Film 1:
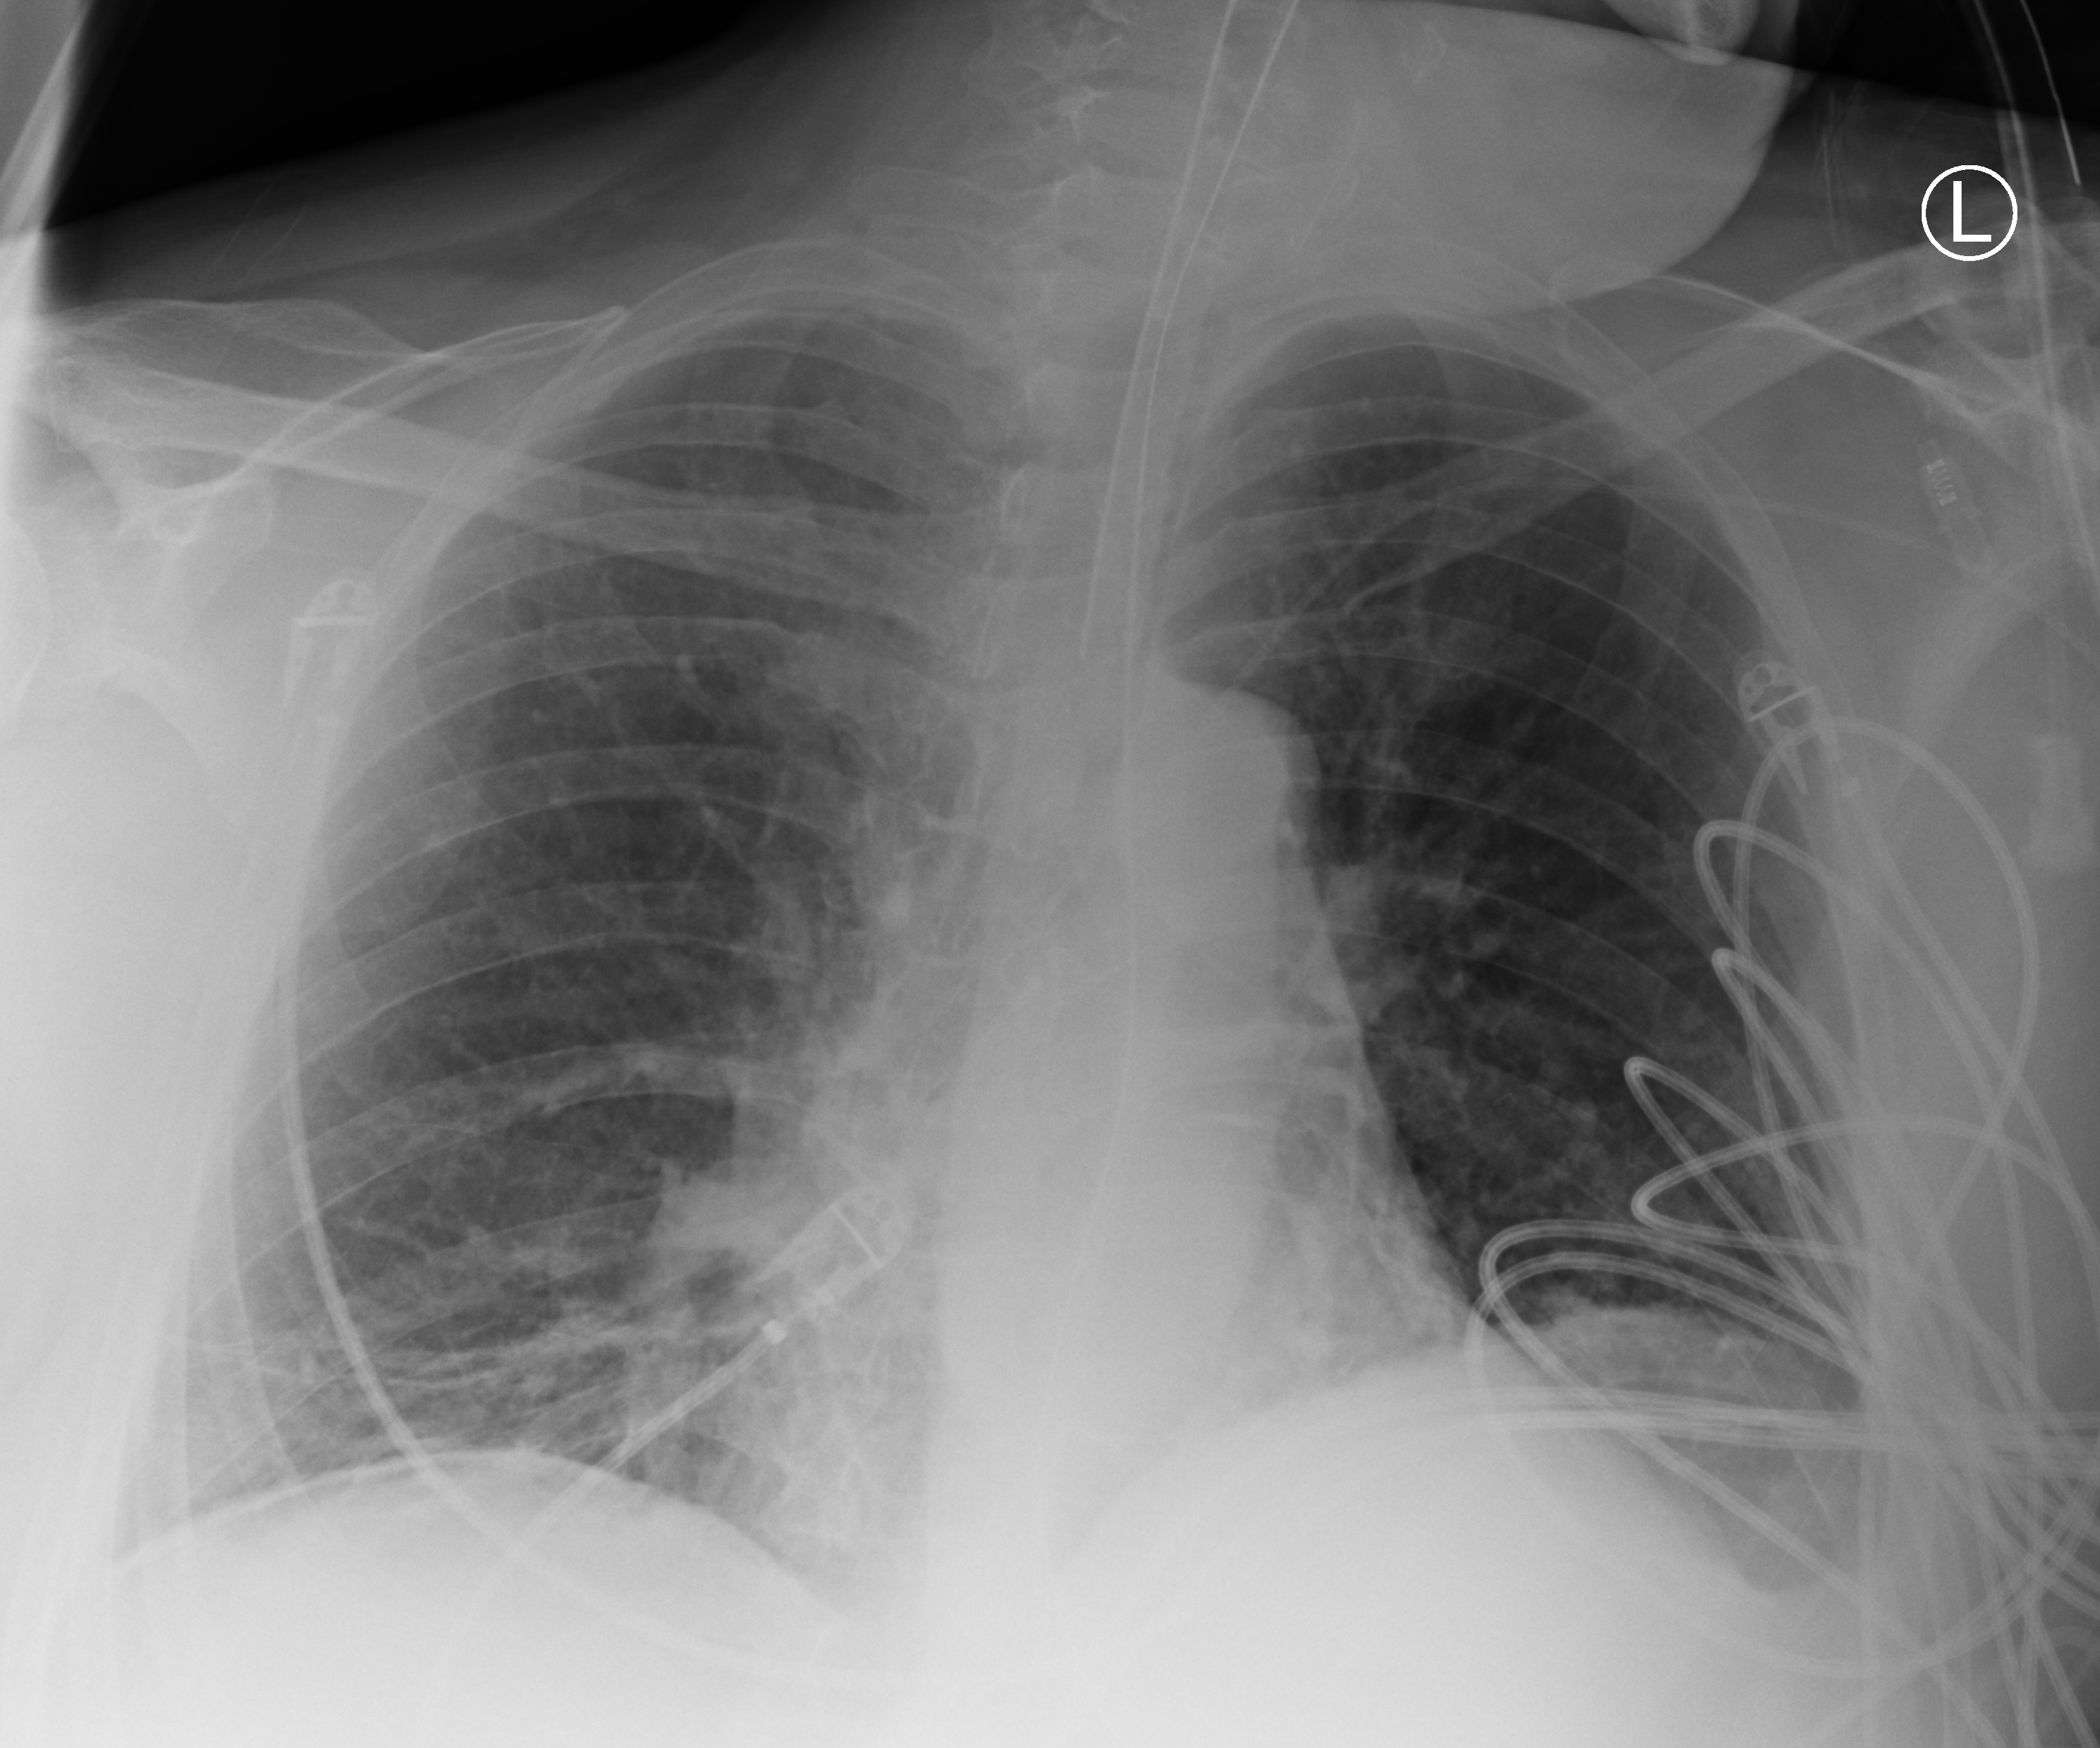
Frontal chest film.
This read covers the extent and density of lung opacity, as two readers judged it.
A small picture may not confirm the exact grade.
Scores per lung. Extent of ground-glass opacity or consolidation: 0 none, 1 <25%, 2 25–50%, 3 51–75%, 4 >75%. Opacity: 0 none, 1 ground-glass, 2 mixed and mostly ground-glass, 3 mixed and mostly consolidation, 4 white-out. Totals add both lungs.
{"reads": [{"right_extent": 1, "right_opacity": 1, "left_extent": 0, "left_opacity": 0}, {"right_extent": 1, "right_opacity": 1, "left_extent": 0, "left_opacity": 0}]}
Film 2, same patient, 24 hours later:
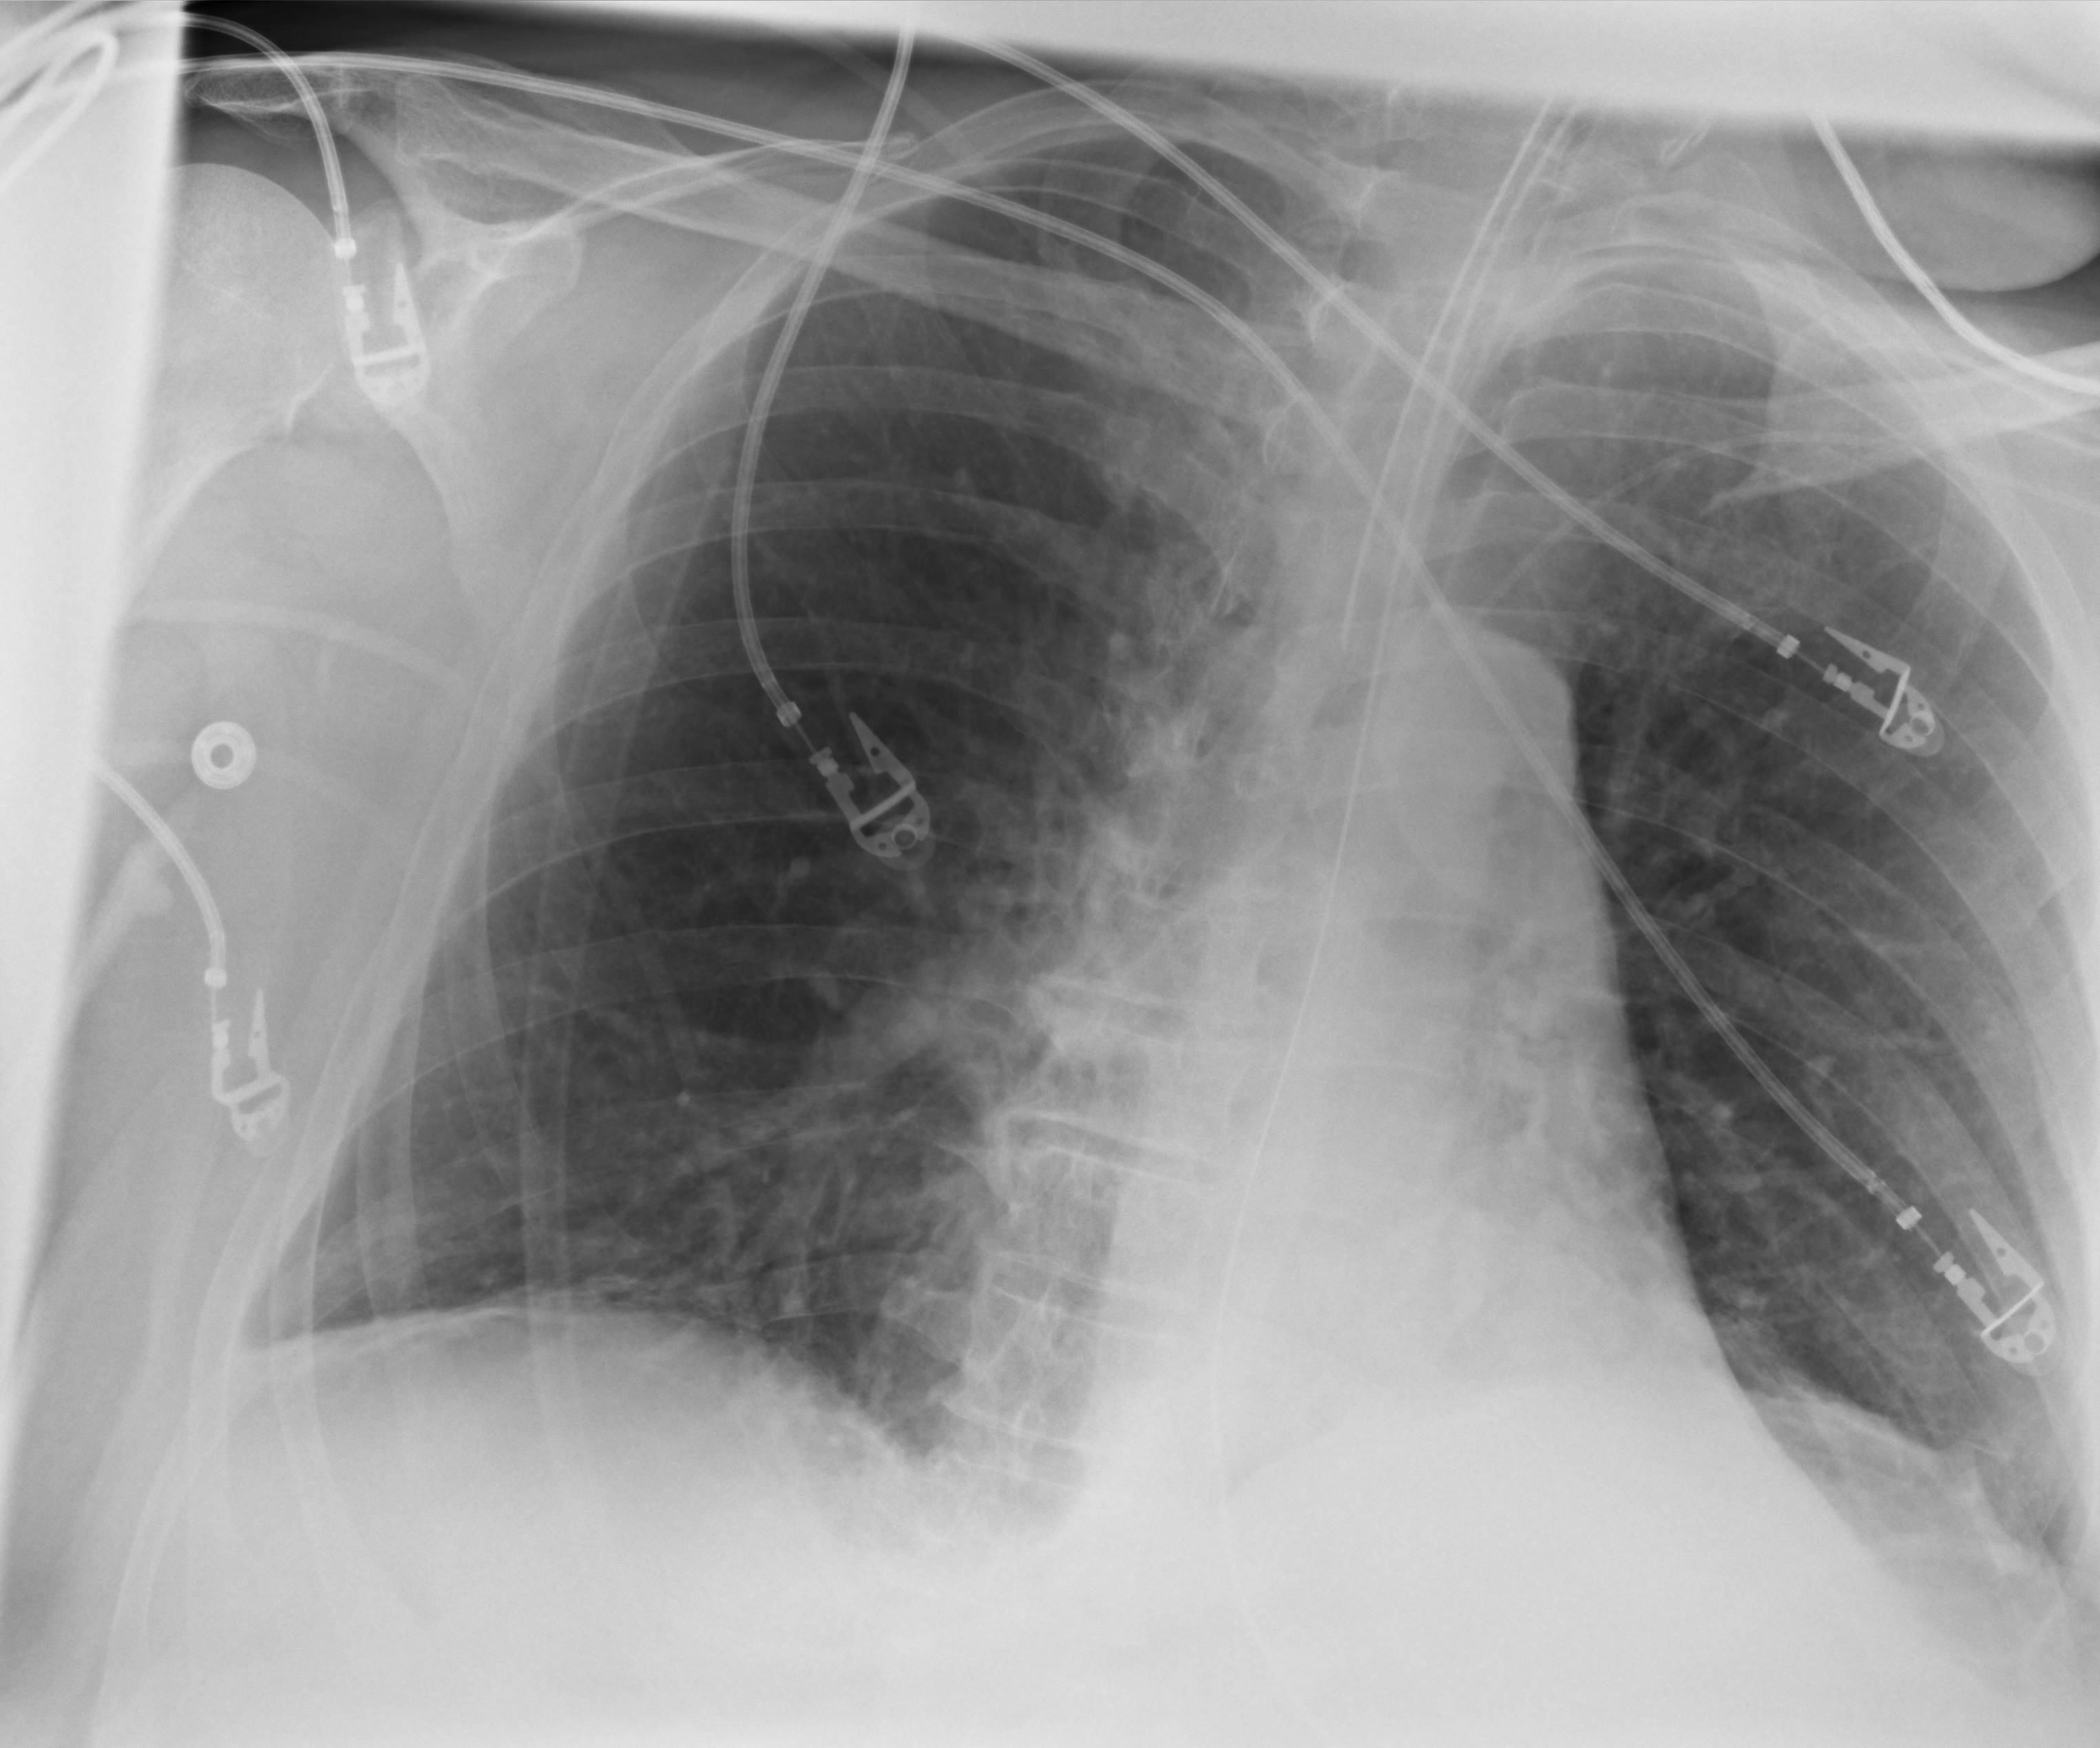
{"reads": [{"right_extent": 1, "right_opacity": 1, "left_extent": 1, "left_opacity": 1}, {"right_extent": 1, "right_opacity": 1, "left_extent": 1, "left_opacity": 2}]}
From the first film to the last, mean total extent rose from 1 to 2 of 8.